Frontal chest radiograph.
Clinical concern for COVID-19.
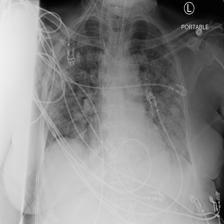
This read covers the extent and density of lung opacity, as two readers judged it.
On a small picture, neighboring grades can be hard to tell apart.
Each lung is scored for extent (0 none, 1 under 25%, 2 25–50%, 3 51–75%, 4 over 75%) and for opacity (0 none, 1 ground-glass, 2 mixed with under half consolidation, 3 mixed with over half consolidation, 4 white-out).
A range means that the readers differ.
Right lung extent 3–4, opacity 2–3; left lung extent 3, opacity 2–3. Mean totals: extent 6.5 of 8, opacity 5 of 8.